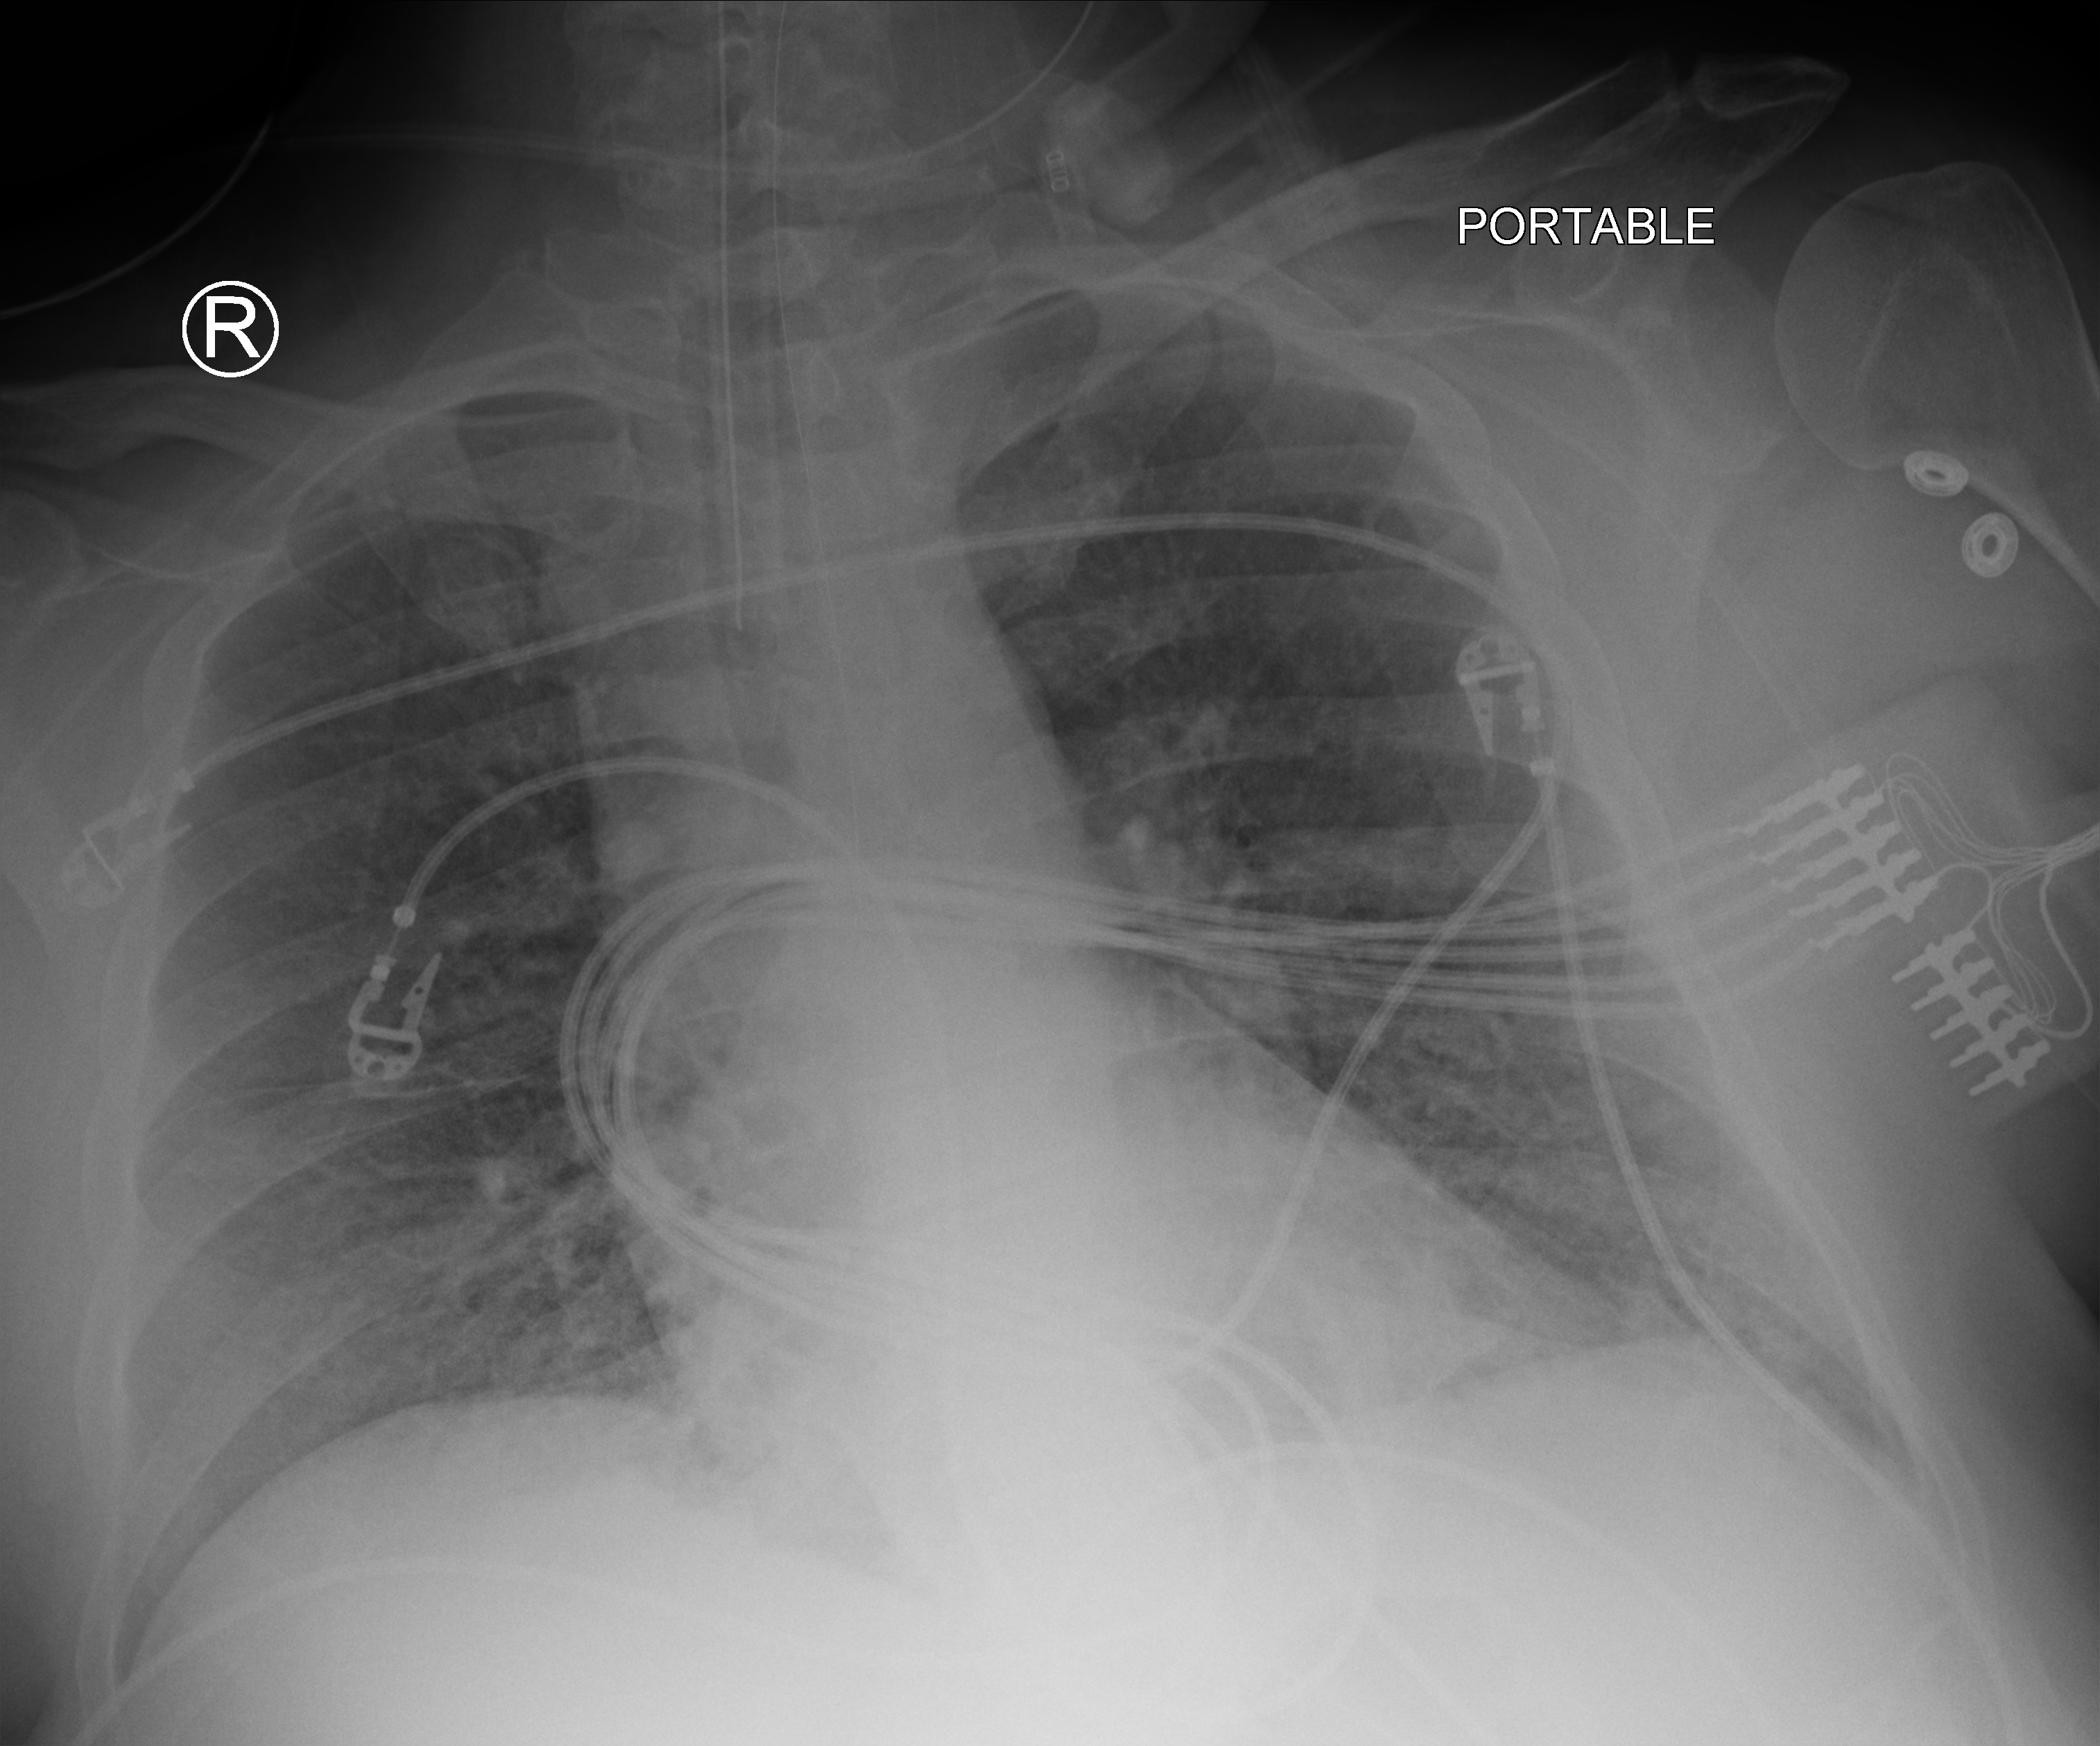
Frontal chest film.
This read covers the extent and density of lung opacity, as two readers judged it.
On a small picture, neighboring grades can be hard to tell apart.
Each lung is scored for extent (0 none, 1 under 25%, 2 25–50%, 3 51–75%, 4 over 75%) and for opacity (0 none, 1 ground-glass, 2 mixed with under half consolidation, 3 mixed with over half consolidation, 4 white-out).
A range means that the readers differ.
Right lung extent 2, opacity 1; left lung extent 2, opacity 1. Mean totals: extent 4 of 8, opacity 2 of 8.